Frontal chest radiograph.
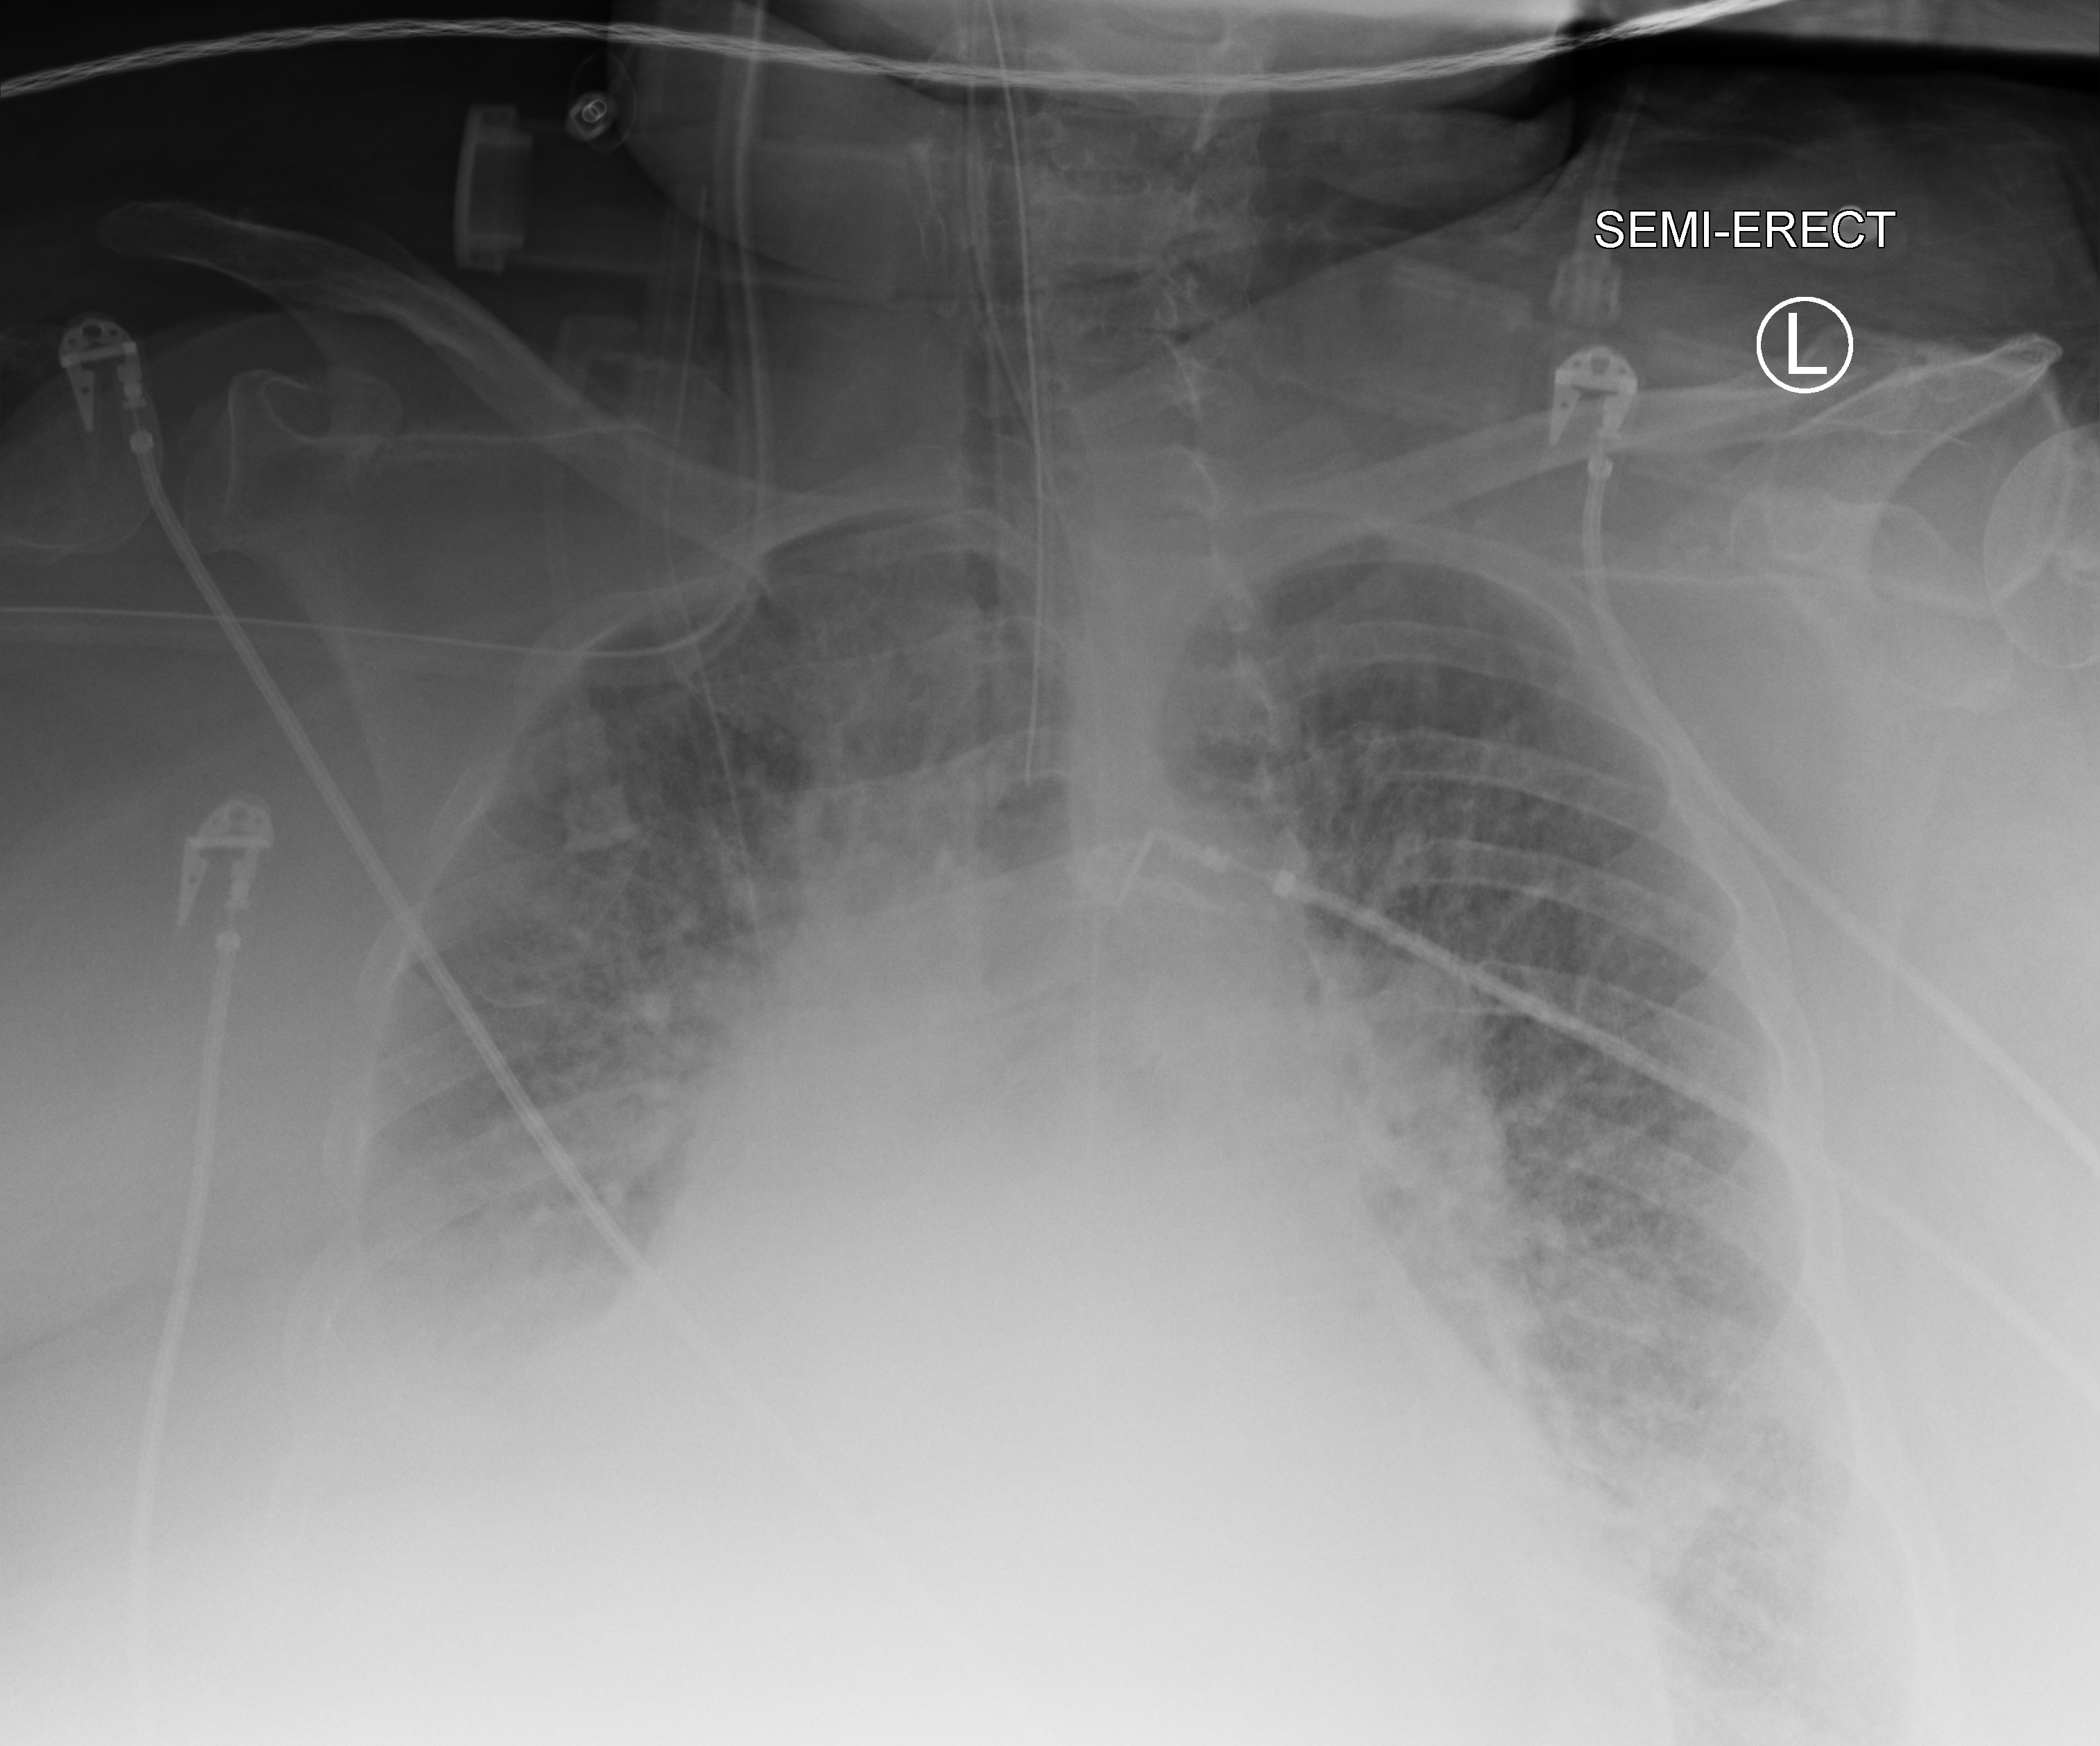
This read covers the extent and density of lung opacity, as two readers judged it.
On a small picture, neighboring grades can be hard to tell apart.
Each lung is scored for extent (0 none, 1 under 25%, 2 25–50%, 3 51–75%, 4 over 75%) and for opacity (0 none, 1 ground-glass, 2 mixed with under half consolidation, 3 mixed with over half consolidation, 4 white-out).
Reader 1: extent right 3, left 3 (total 6); opacity right 2, left 3 (total 5).
Reader 2: extent right 4, left 2 (total 6); opacity right 2, left 2 (total 4).